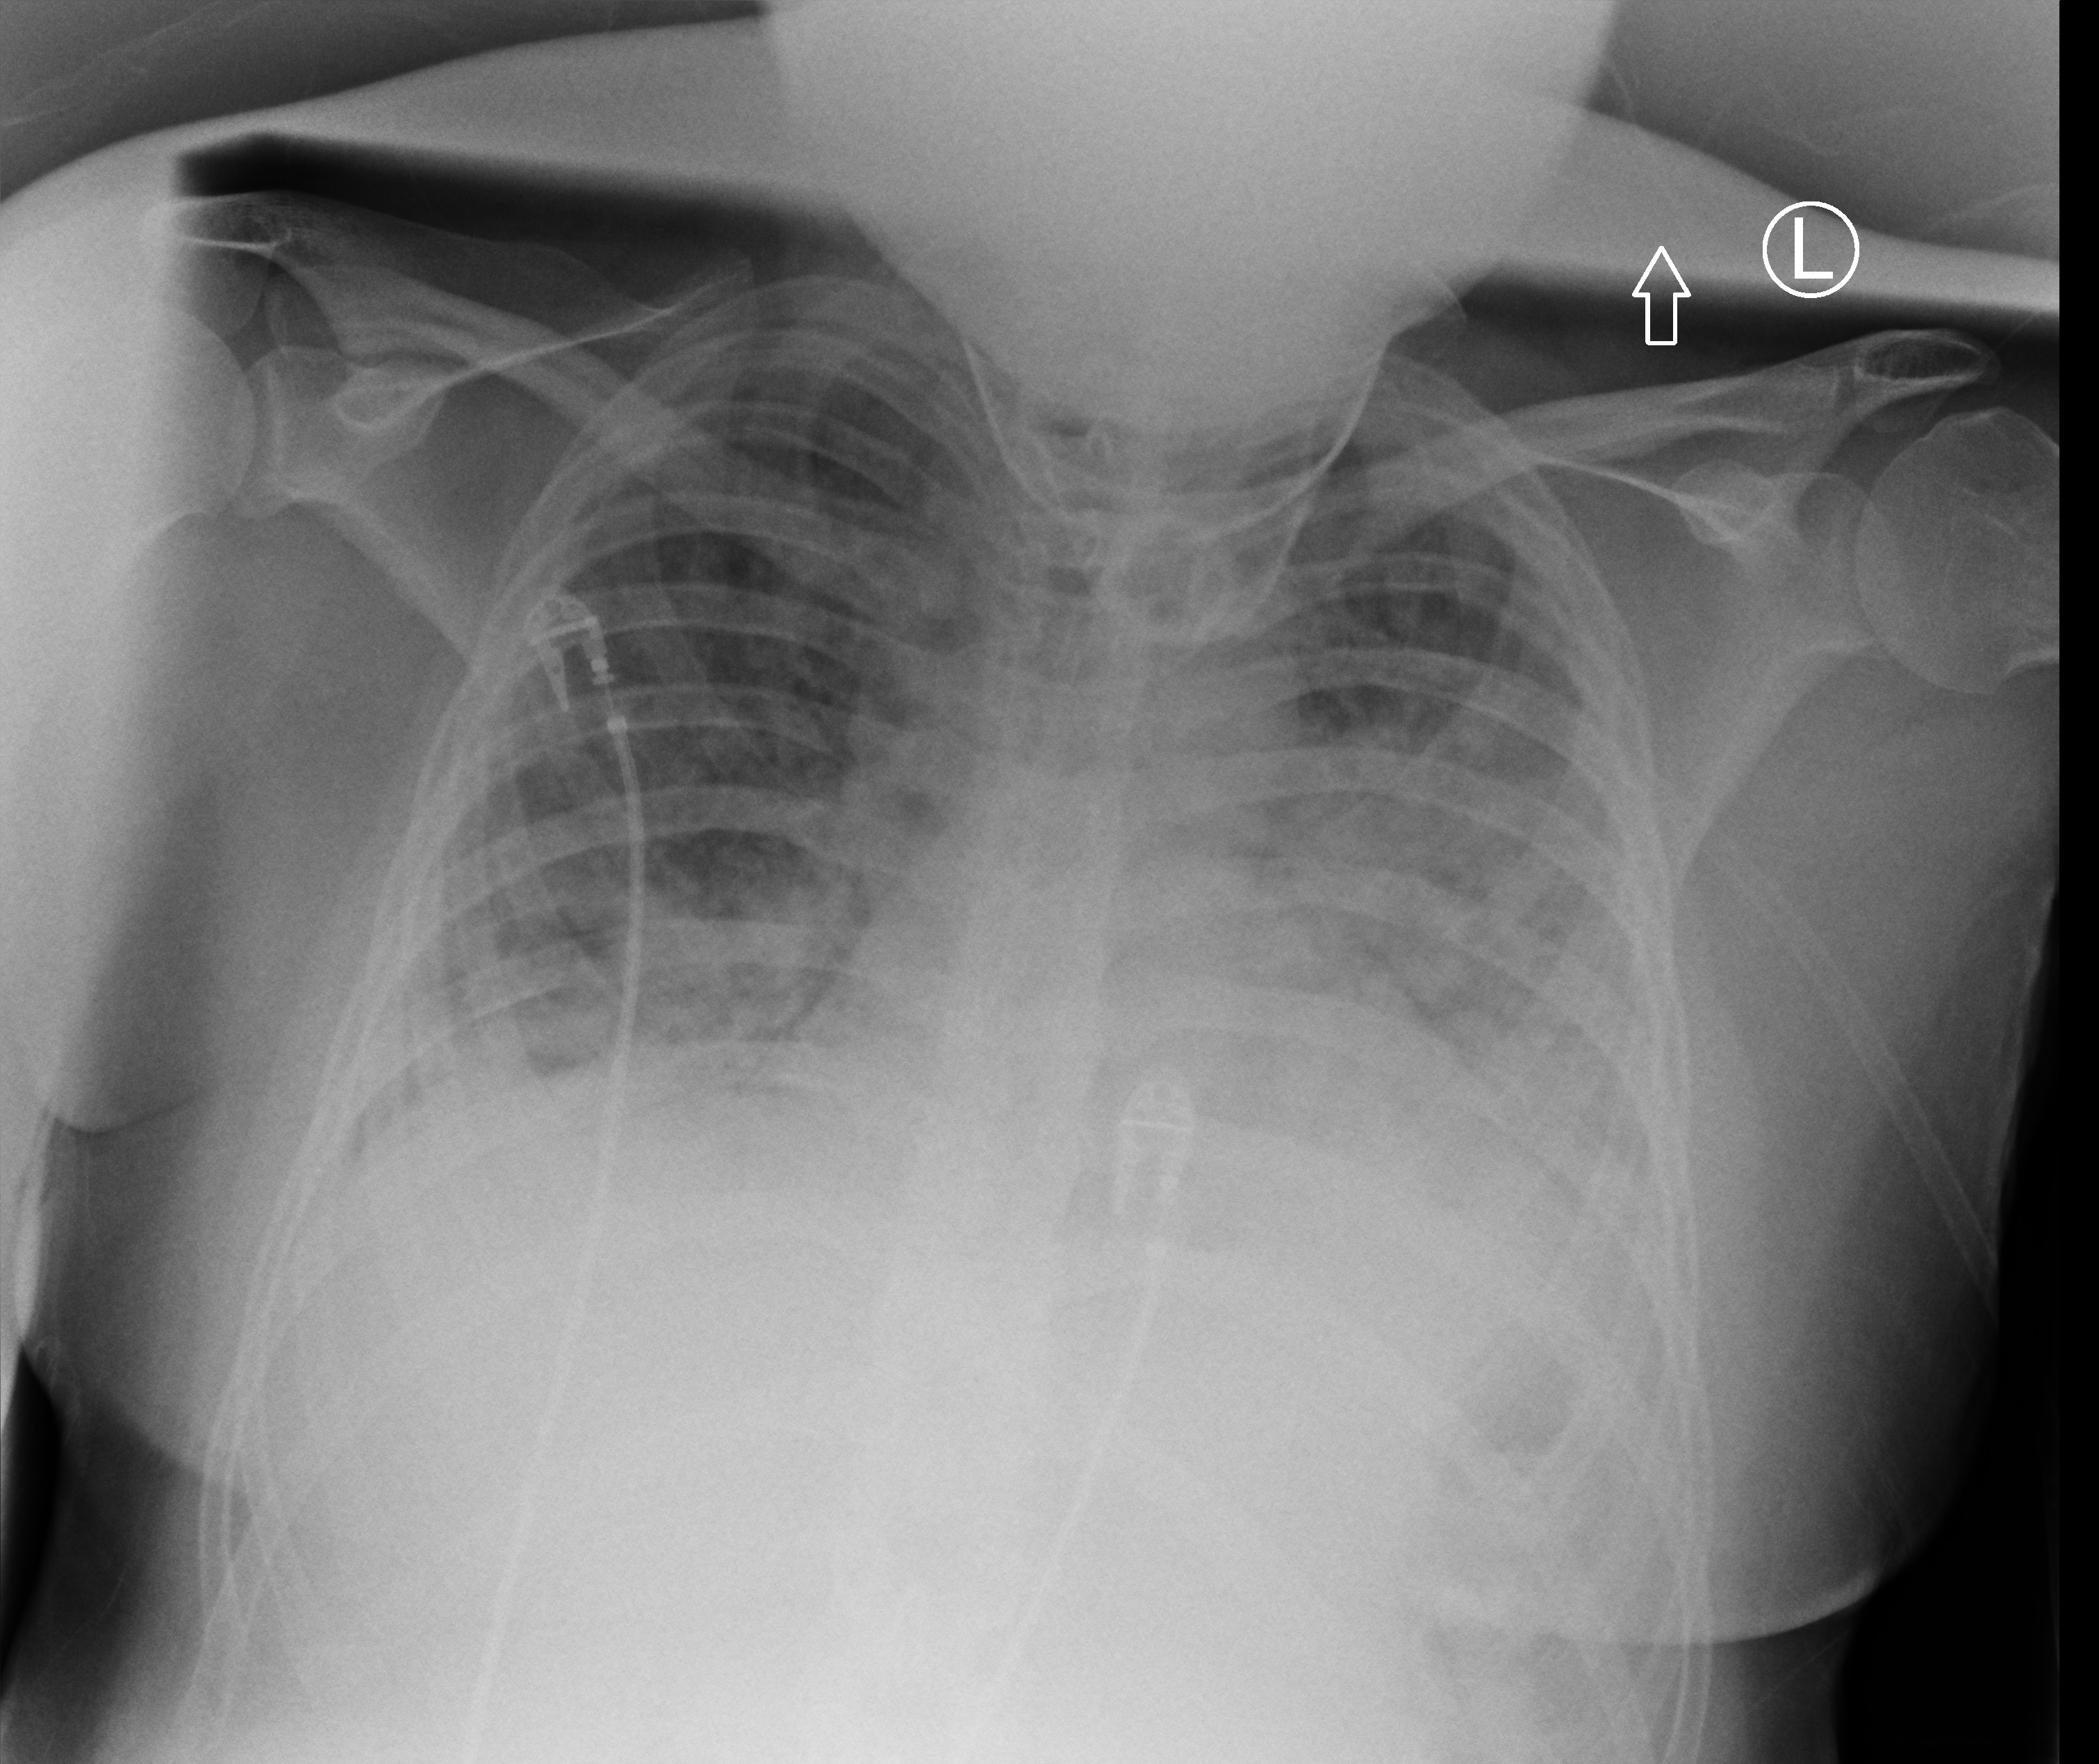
Frontal chest film.
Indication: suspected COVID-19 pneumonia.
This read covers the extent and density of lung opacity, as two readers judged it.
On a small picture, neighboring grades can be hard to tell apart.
Right lung: one reader saw mixed opacity, mostly ground-glass, involving 51–75%; the other saw mixed opacity, mostly consolidation, involving 25–50%. Left lung: one reader saw mixed opacity, mostly ground-glass, involving 51–75%; the other saw mixed opacity, mostly consolidation, involving 51–75%.